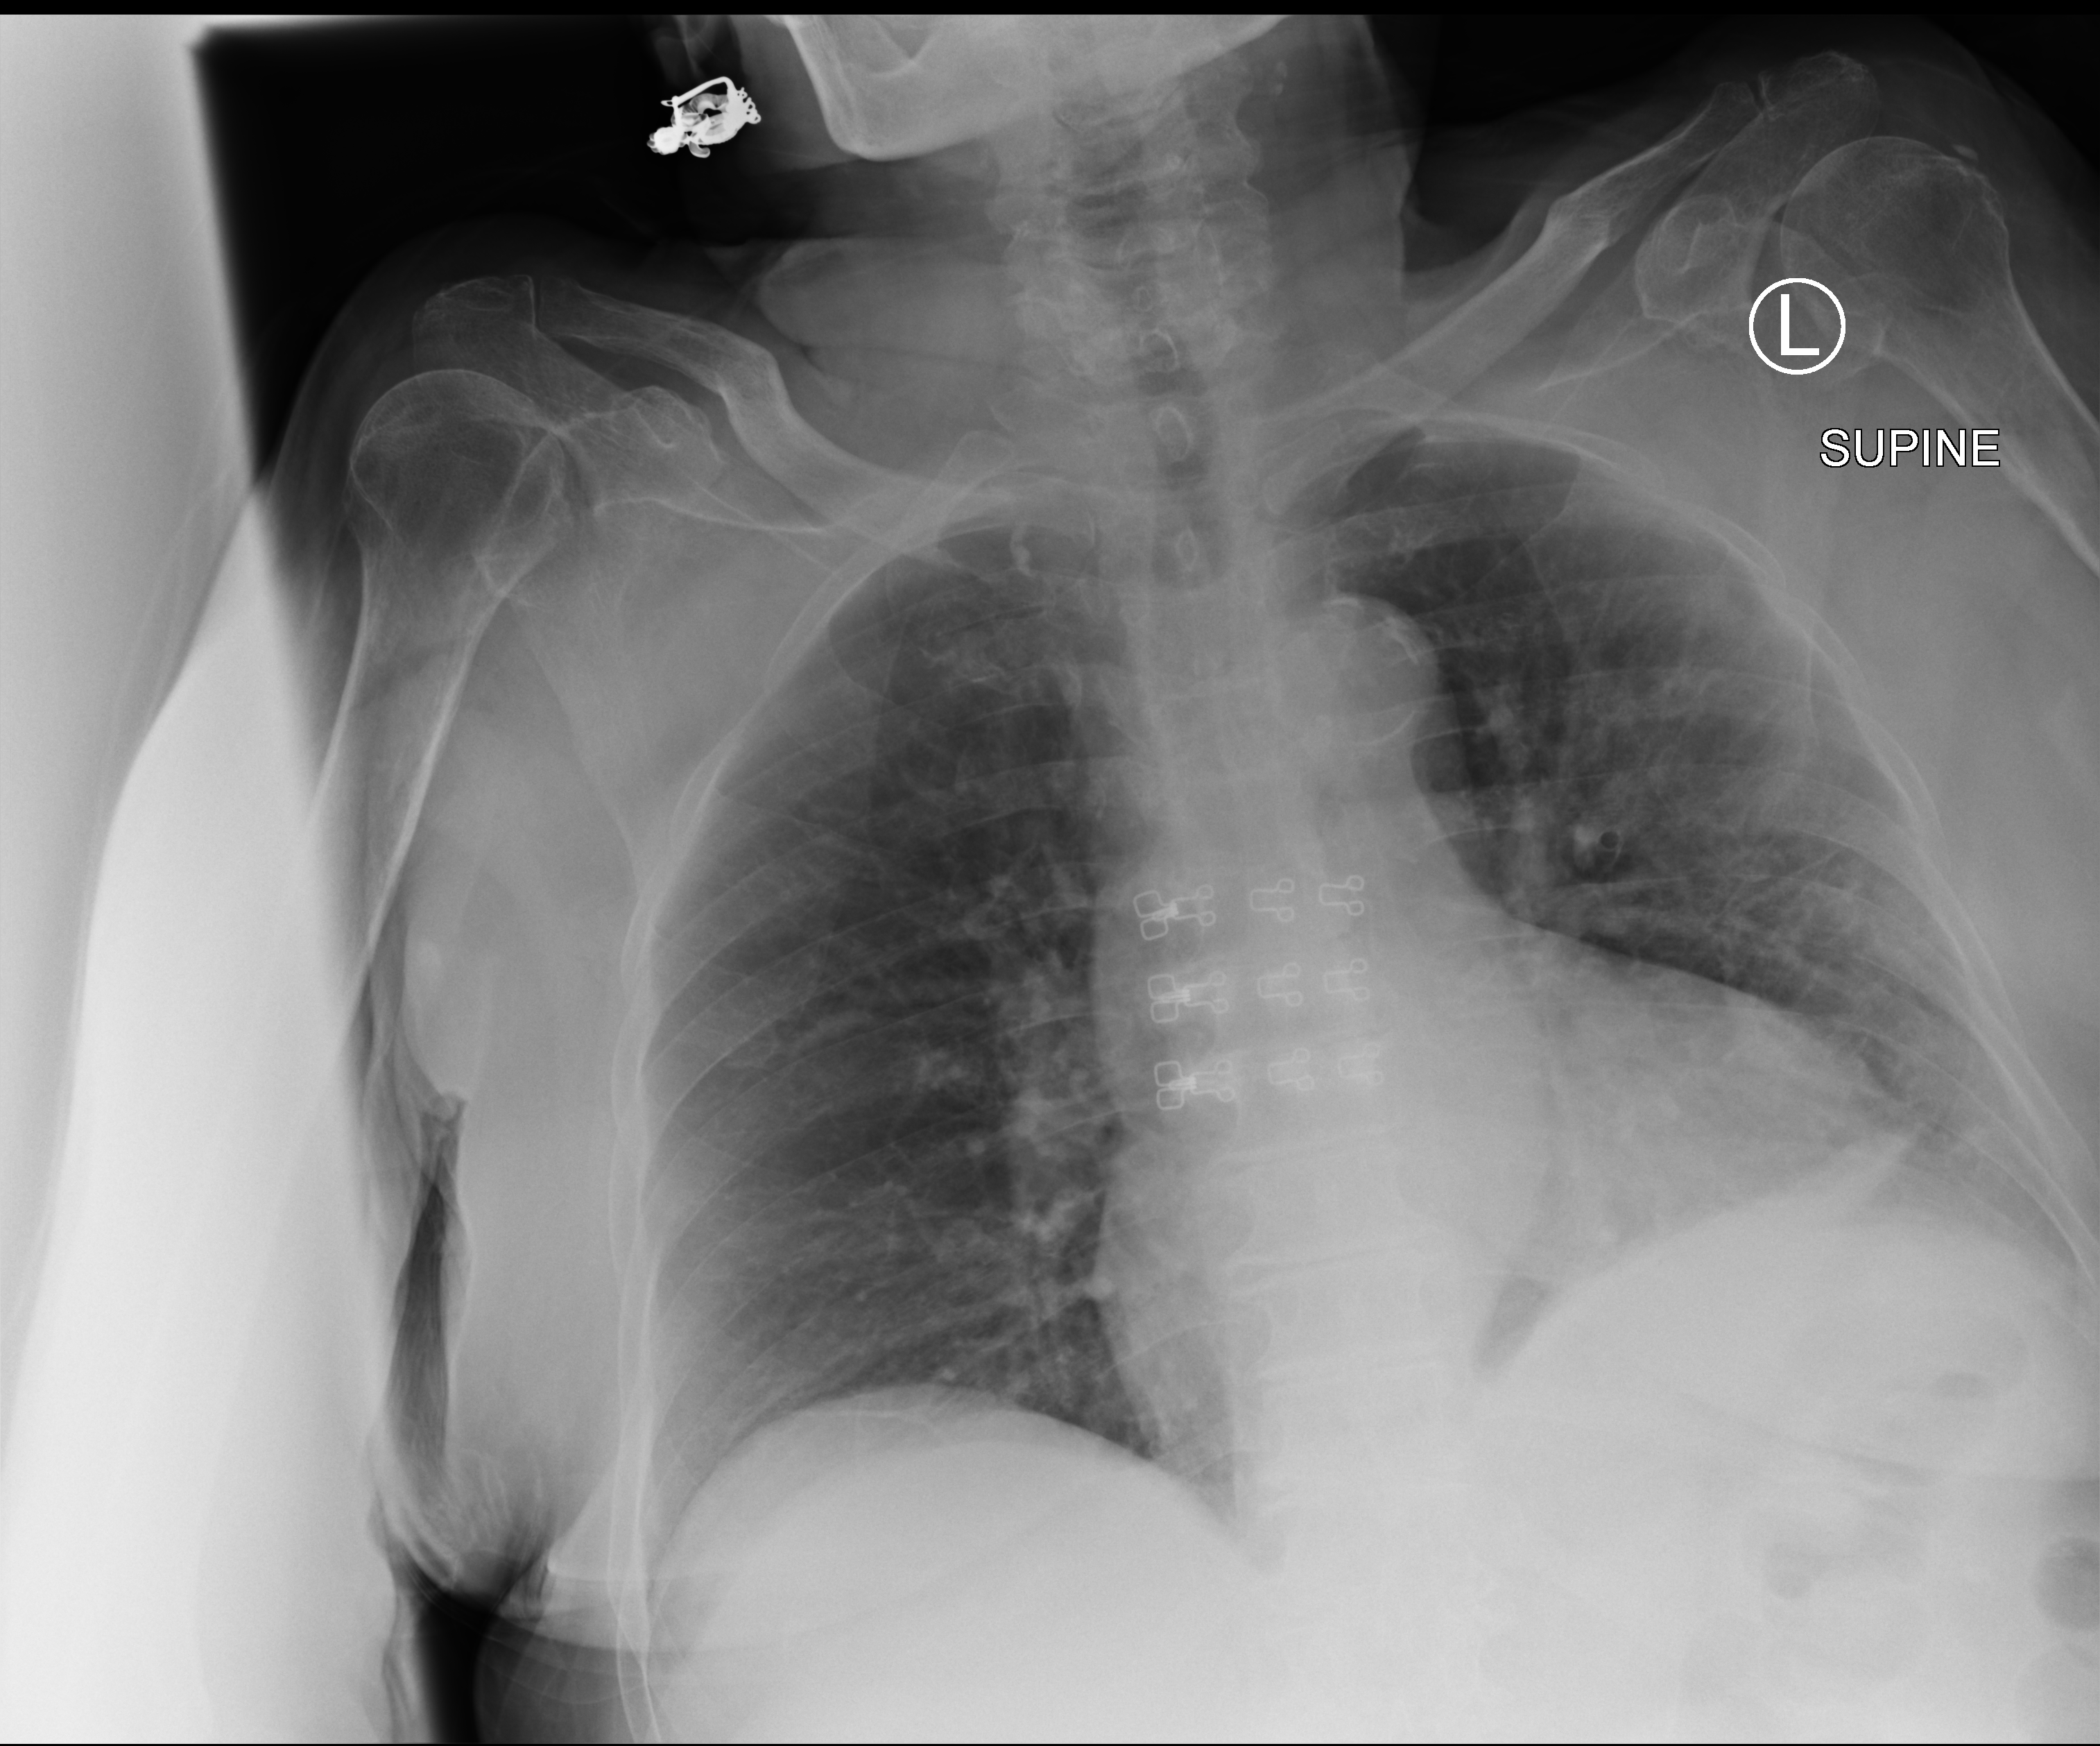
Chest X-ray, frontal view.
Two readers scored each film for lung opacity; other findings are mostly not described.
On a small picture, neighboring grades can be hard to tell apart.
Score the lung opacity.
Right lung: clear to one reader; ground-glass opacity involving under 25% to the other. Left lung: one reader saw ground-glass opacity, involving 51–75%; the other saw mixed opacity, mostly ground-glass, involving over 75%.